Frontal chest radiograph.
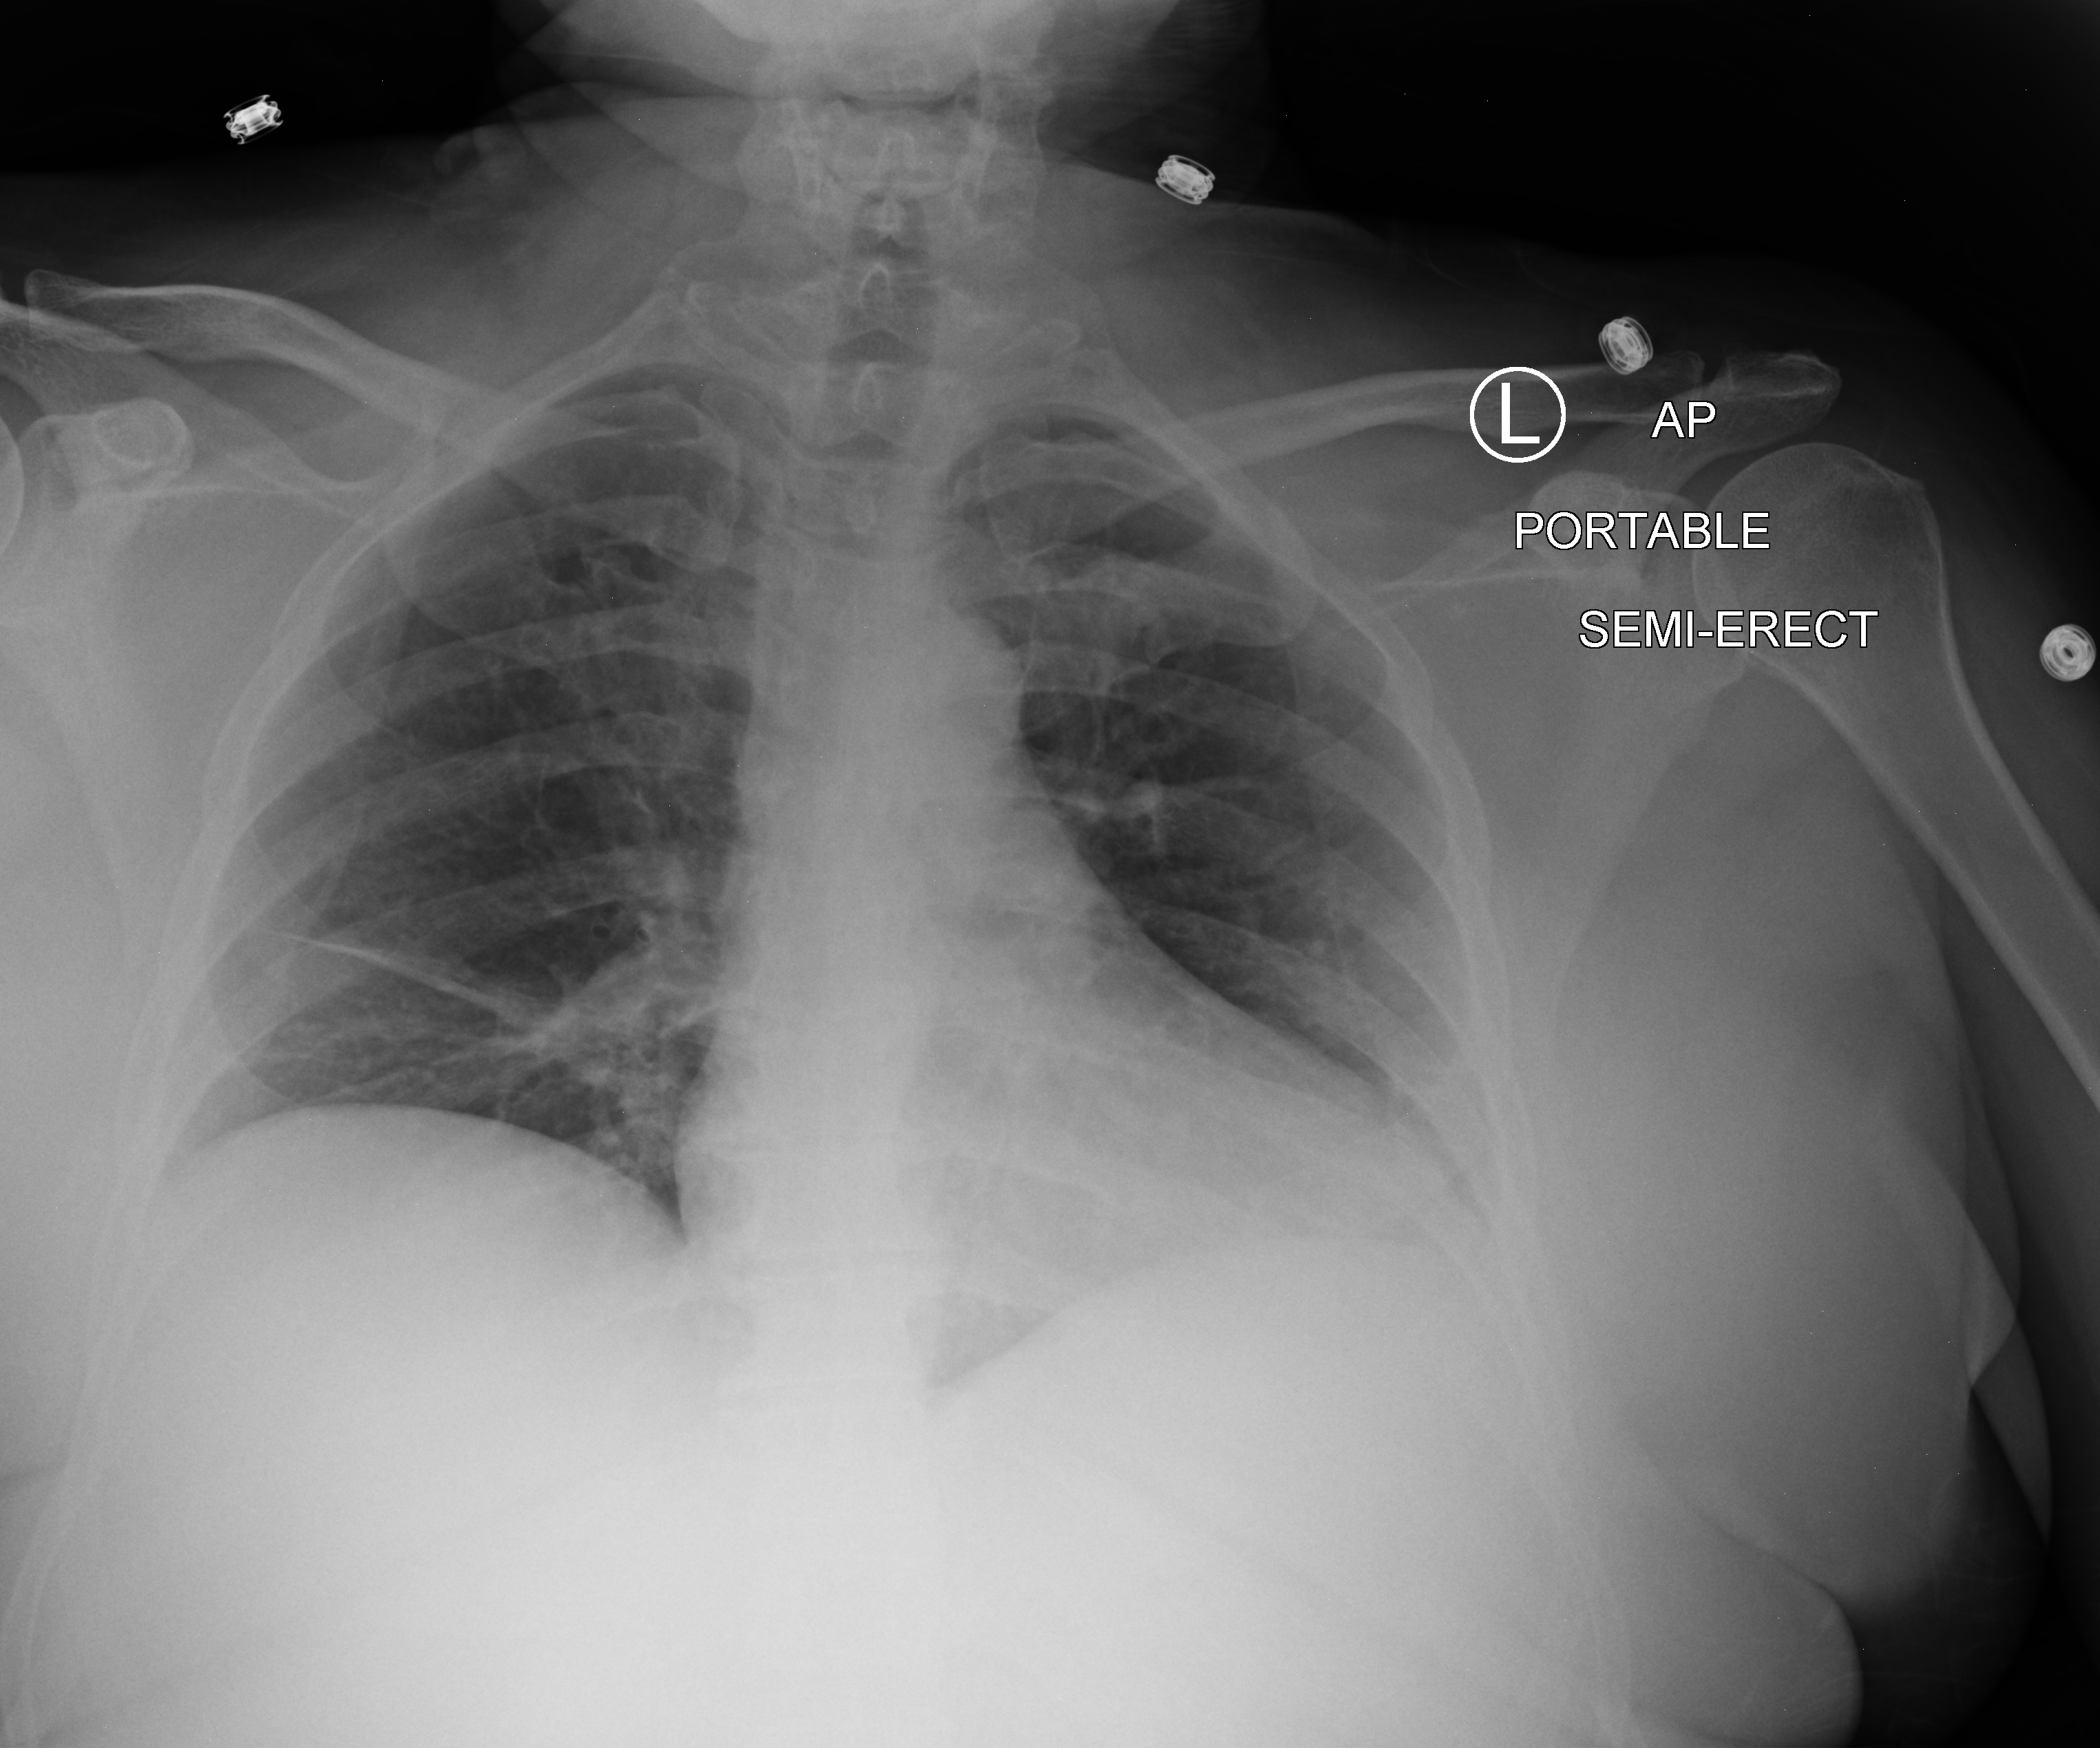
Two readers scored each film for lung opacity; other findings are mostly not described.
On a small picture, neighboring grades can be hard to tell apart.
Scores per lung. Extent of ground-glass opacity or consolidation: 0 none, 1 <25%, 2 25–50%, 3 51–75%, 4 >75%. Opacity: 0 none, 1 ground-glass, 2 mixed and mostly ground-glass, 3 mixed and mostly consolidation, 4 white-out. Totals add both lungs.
{"reads": [{"right_extent": 0, "right_opacity": 0, "left_extent": 1, "left_opacity": 2}, {"right_extent": 0, "right_opacity": 0, "left_extent": 0, "left_opacity": 0}]}